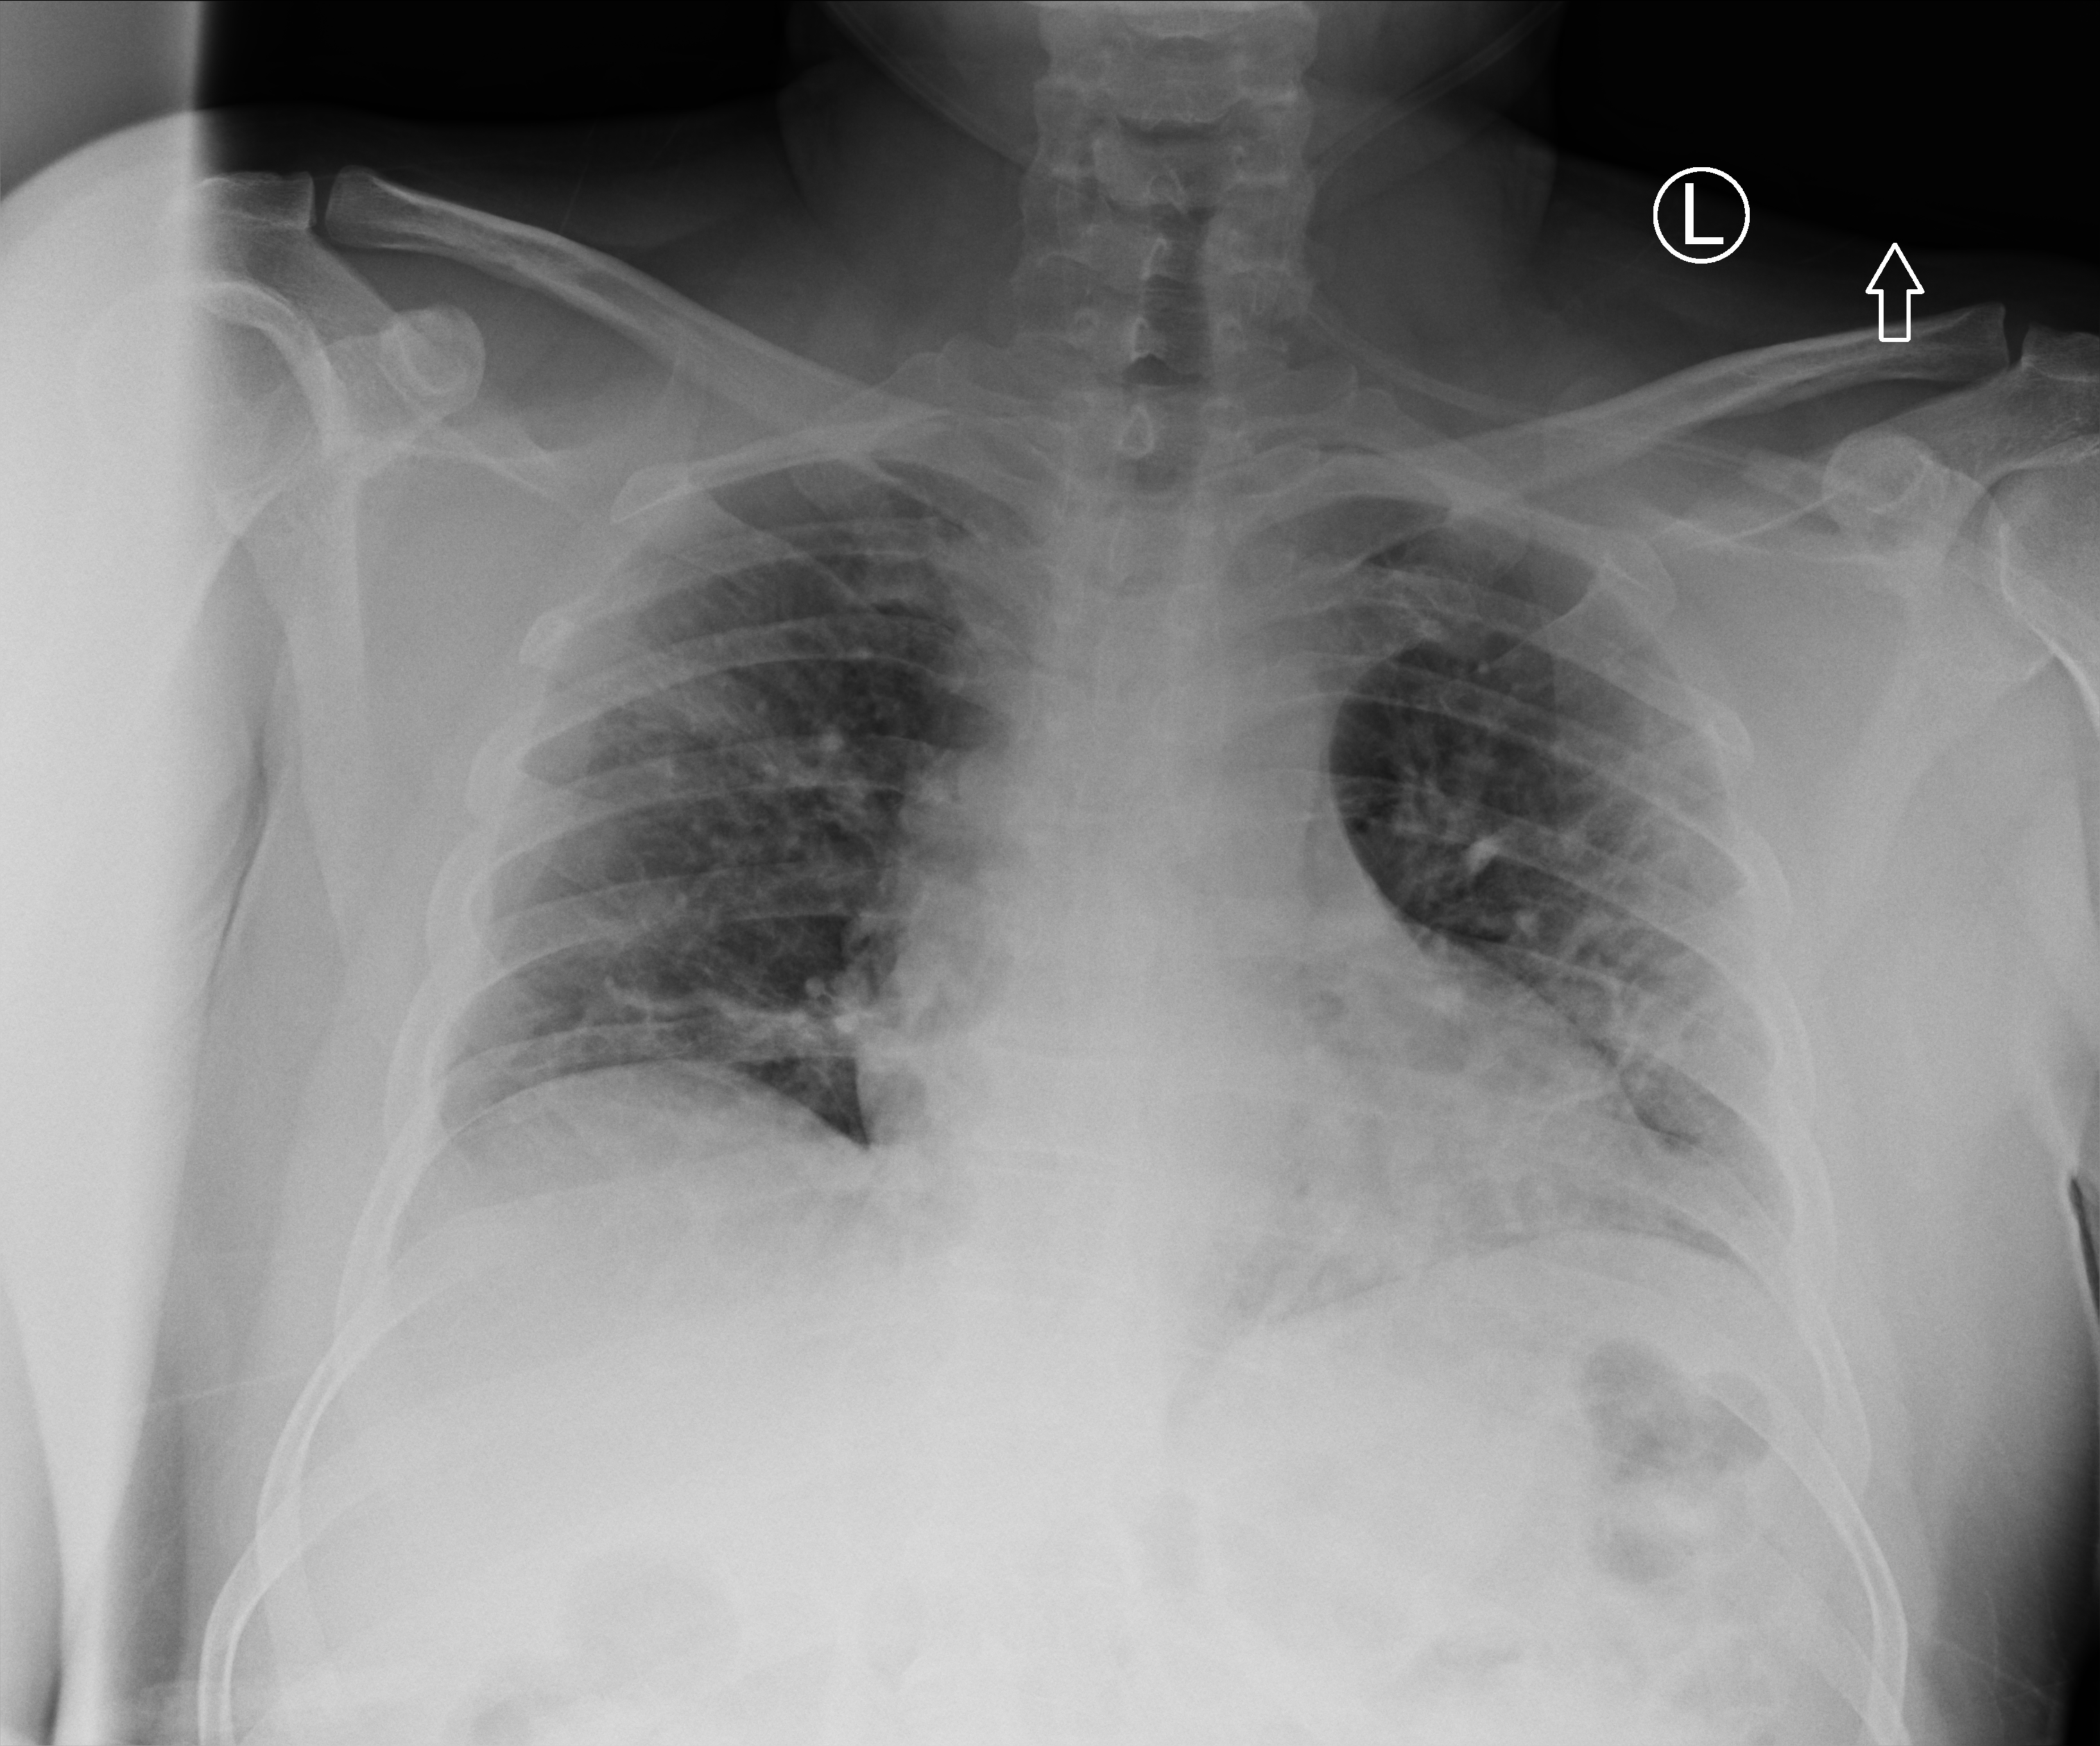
Frontal chest film.
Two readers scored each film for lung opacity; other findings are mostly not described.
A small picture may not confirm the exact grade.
Right lung: one reader saw ground-glass opacity, involving 25–50%; the other saw mixed opacity, mostly ground-glass, involving 51–75%. Left lung: mixed opacity, mostly ground-glass, involving 51–75%.